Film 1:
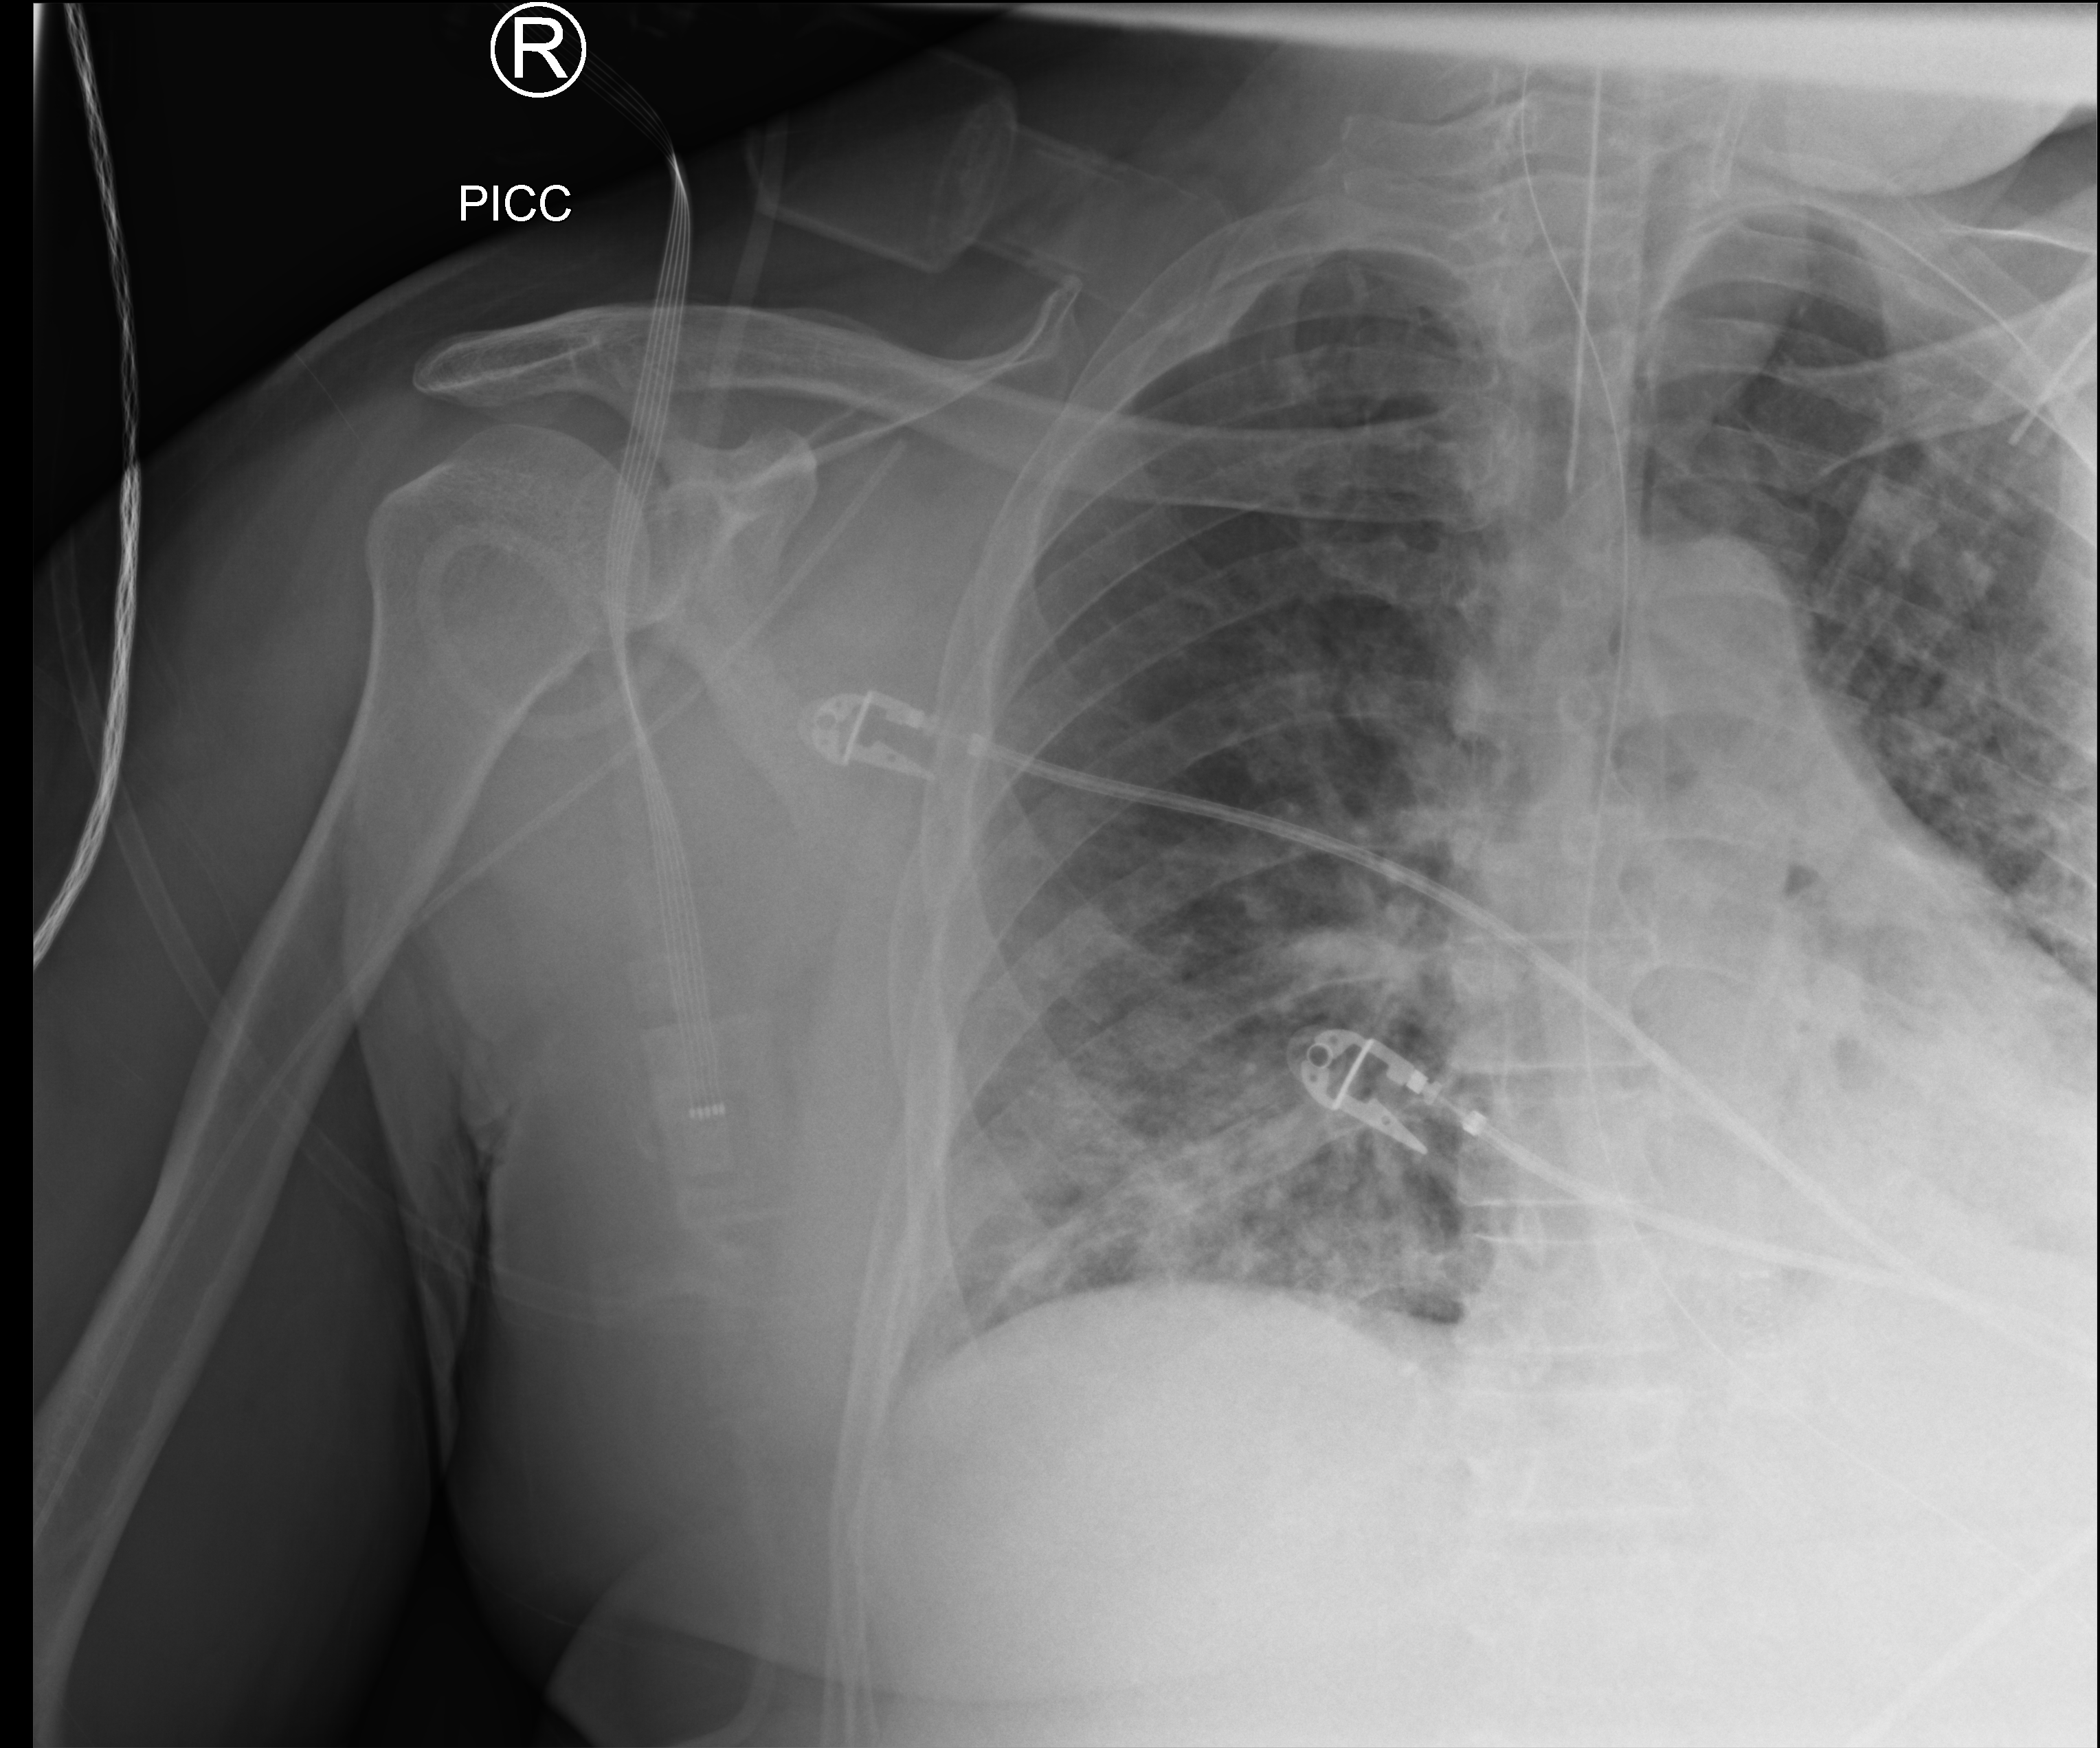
Frontal chest radiograph.
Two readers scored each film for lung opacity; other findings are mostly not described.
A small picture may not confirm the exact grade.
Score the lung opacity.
Right lung: mixed opacity, mostly ground-glass, involving 25–50%. Left lung: mixed opacity, mostly ground-glass, involving 51–75%.
Note: PICC line check.
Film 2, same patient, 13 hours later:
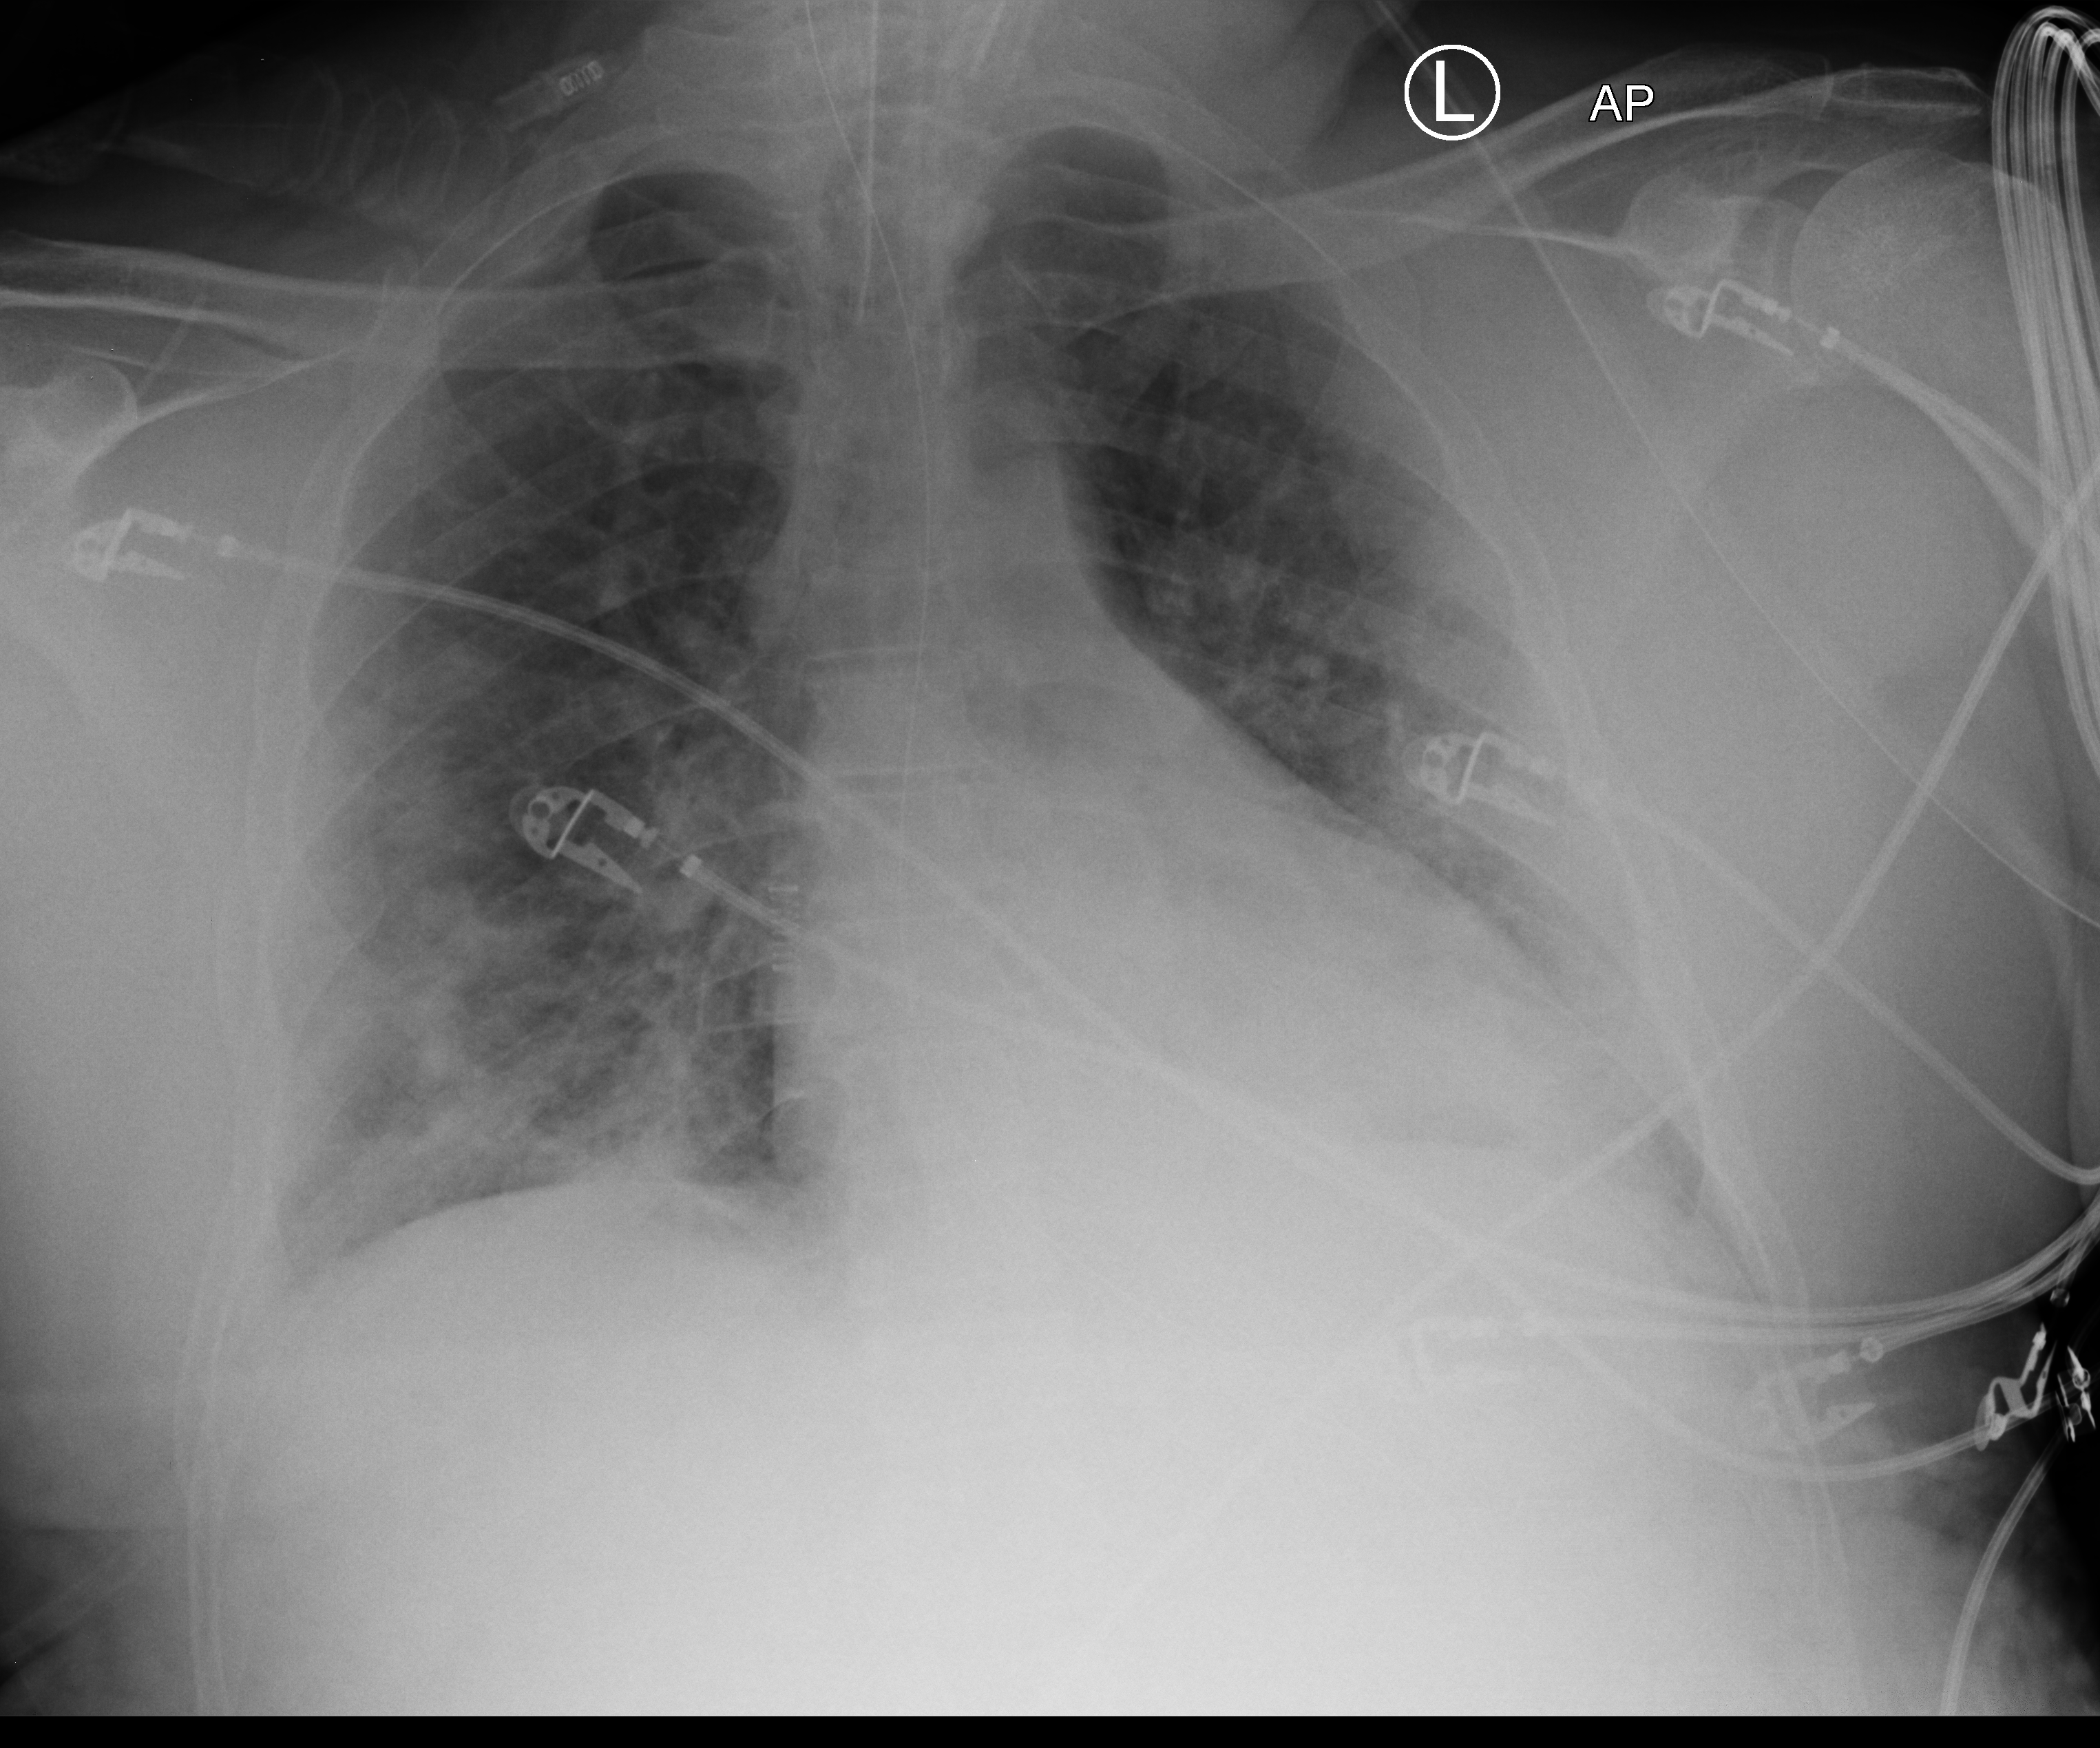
Right lung: mixed opacity, mostly ground-glass, involving 51–75%. Left lung: mixed opacity, mostly consolidation, involving 25–75% (readers differ).
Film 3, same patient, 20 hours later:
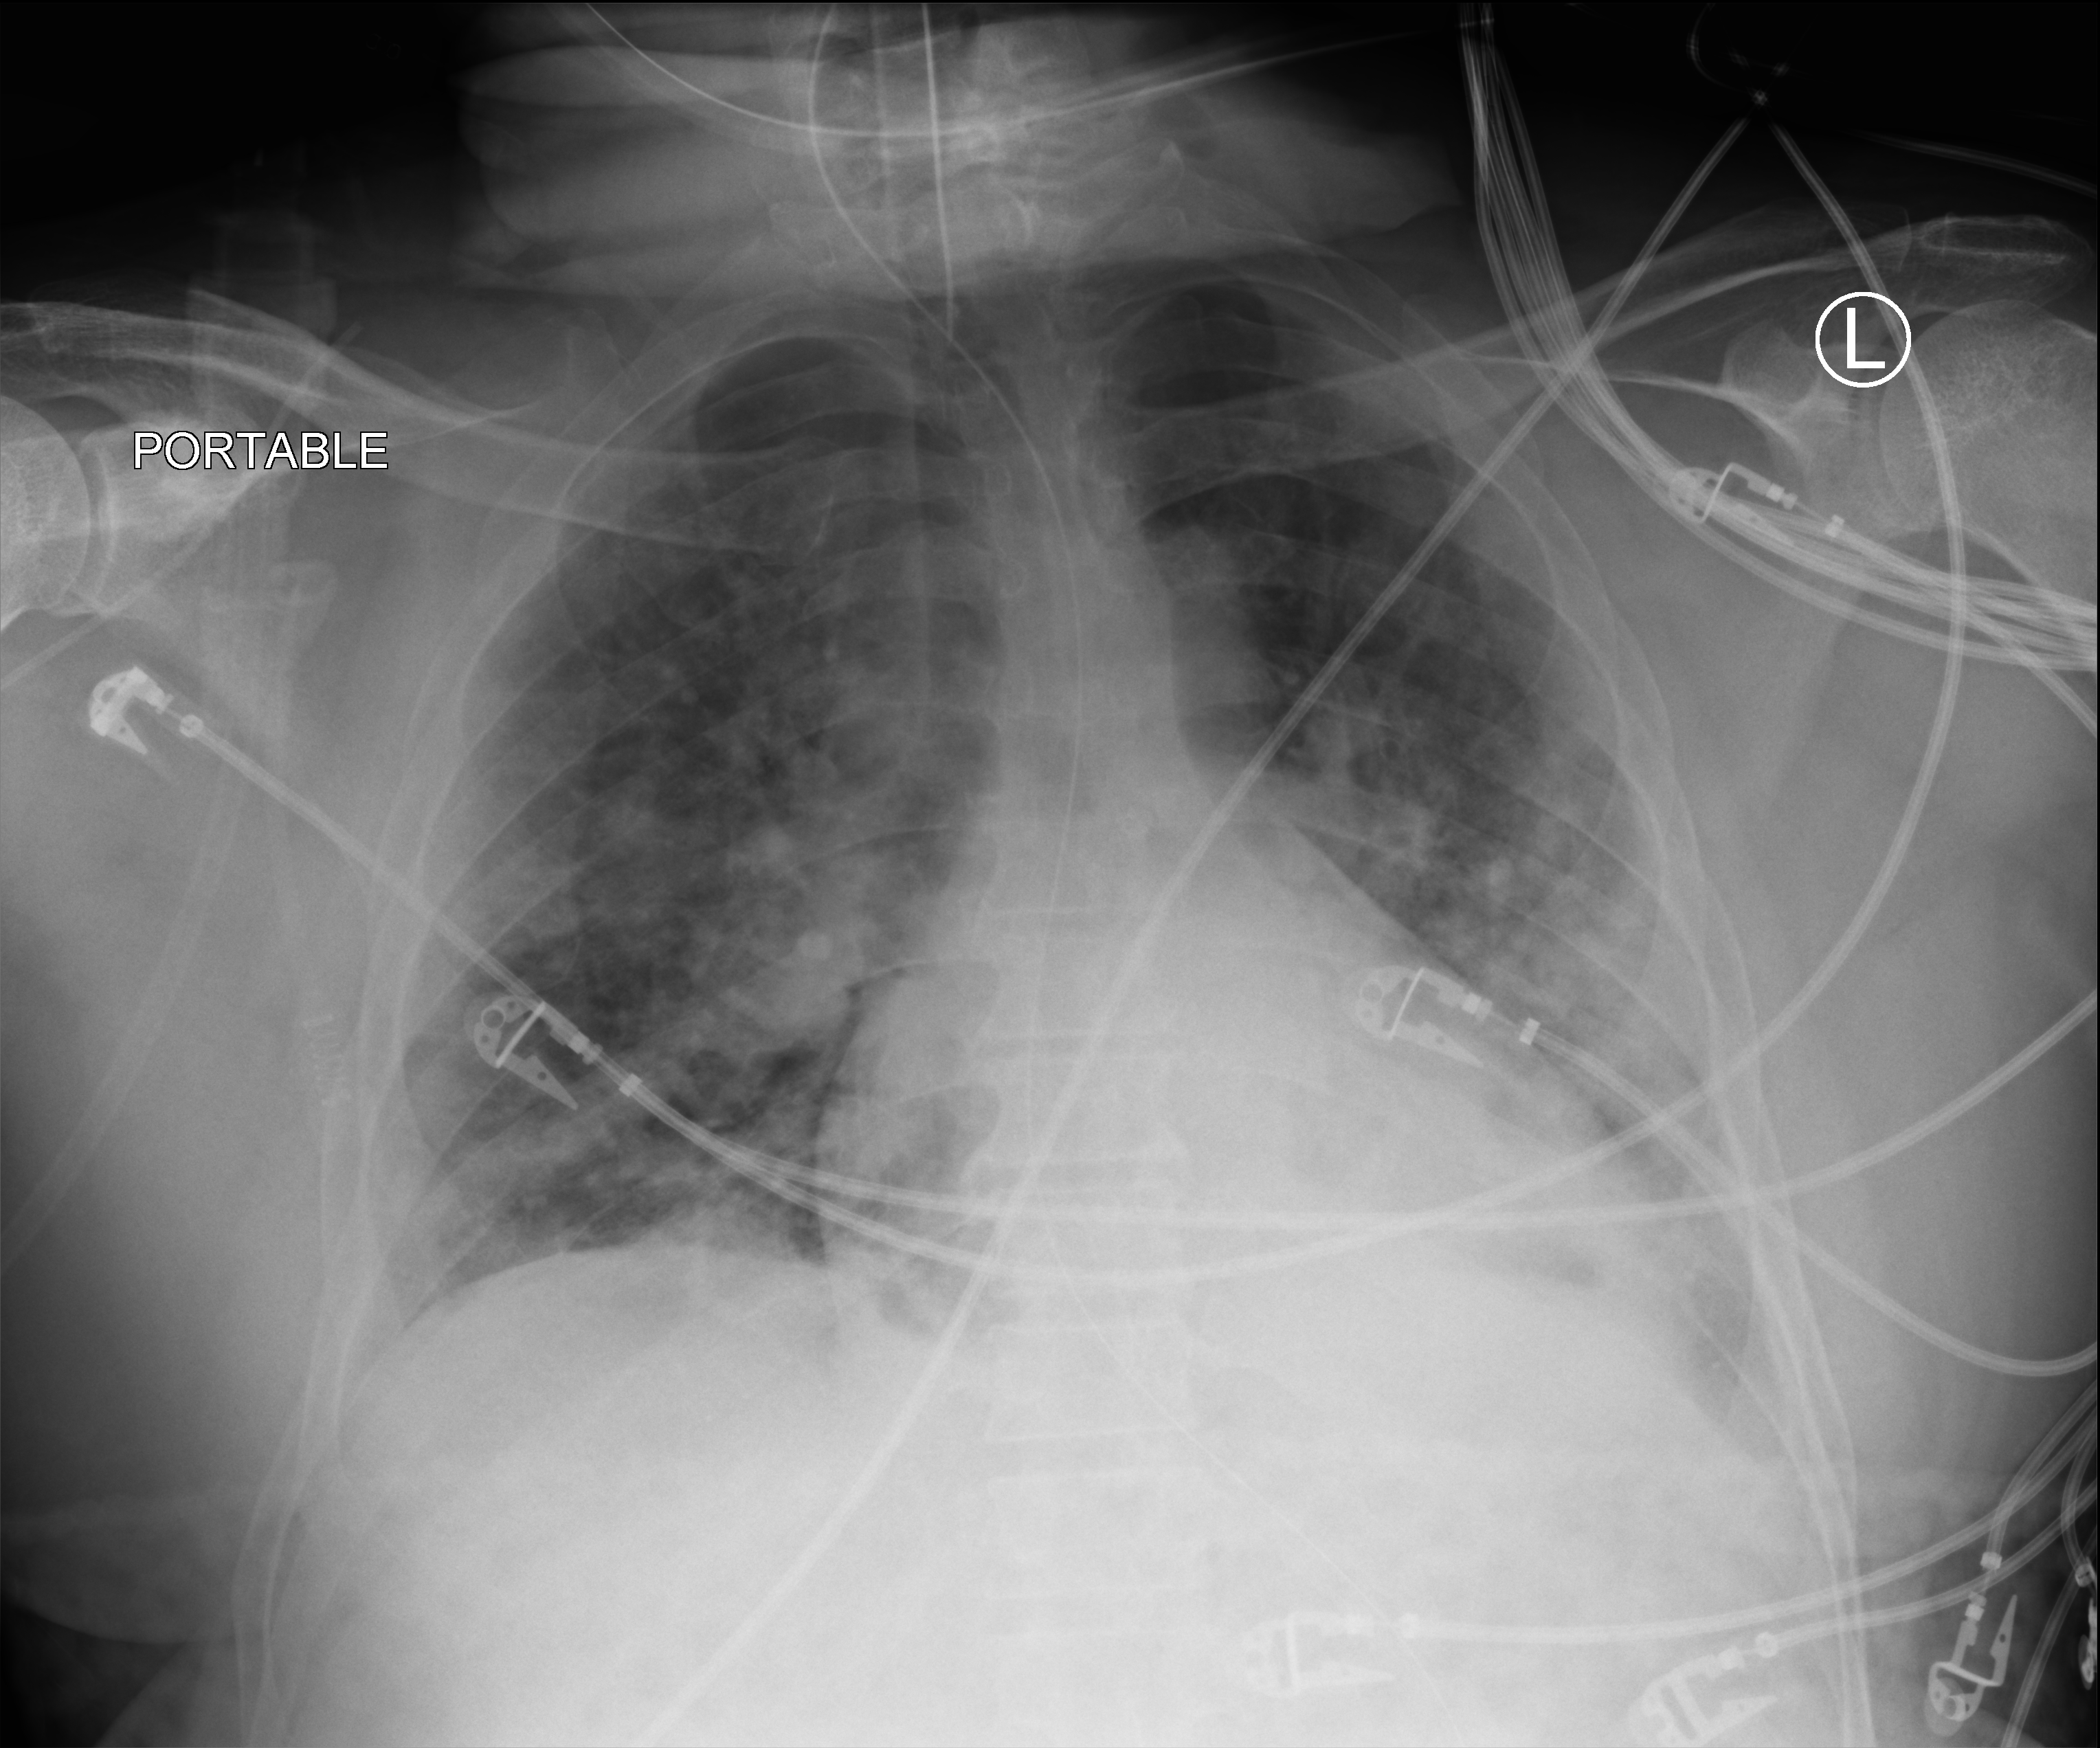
Right lung: mixed opacity, mostly ground-glass, involving 51–75%. Left lung: mixed opacity, mostly consolidation, involving 51–75%.
Mean total extent rose from 5 of 8 on the first film to 6 on the last.